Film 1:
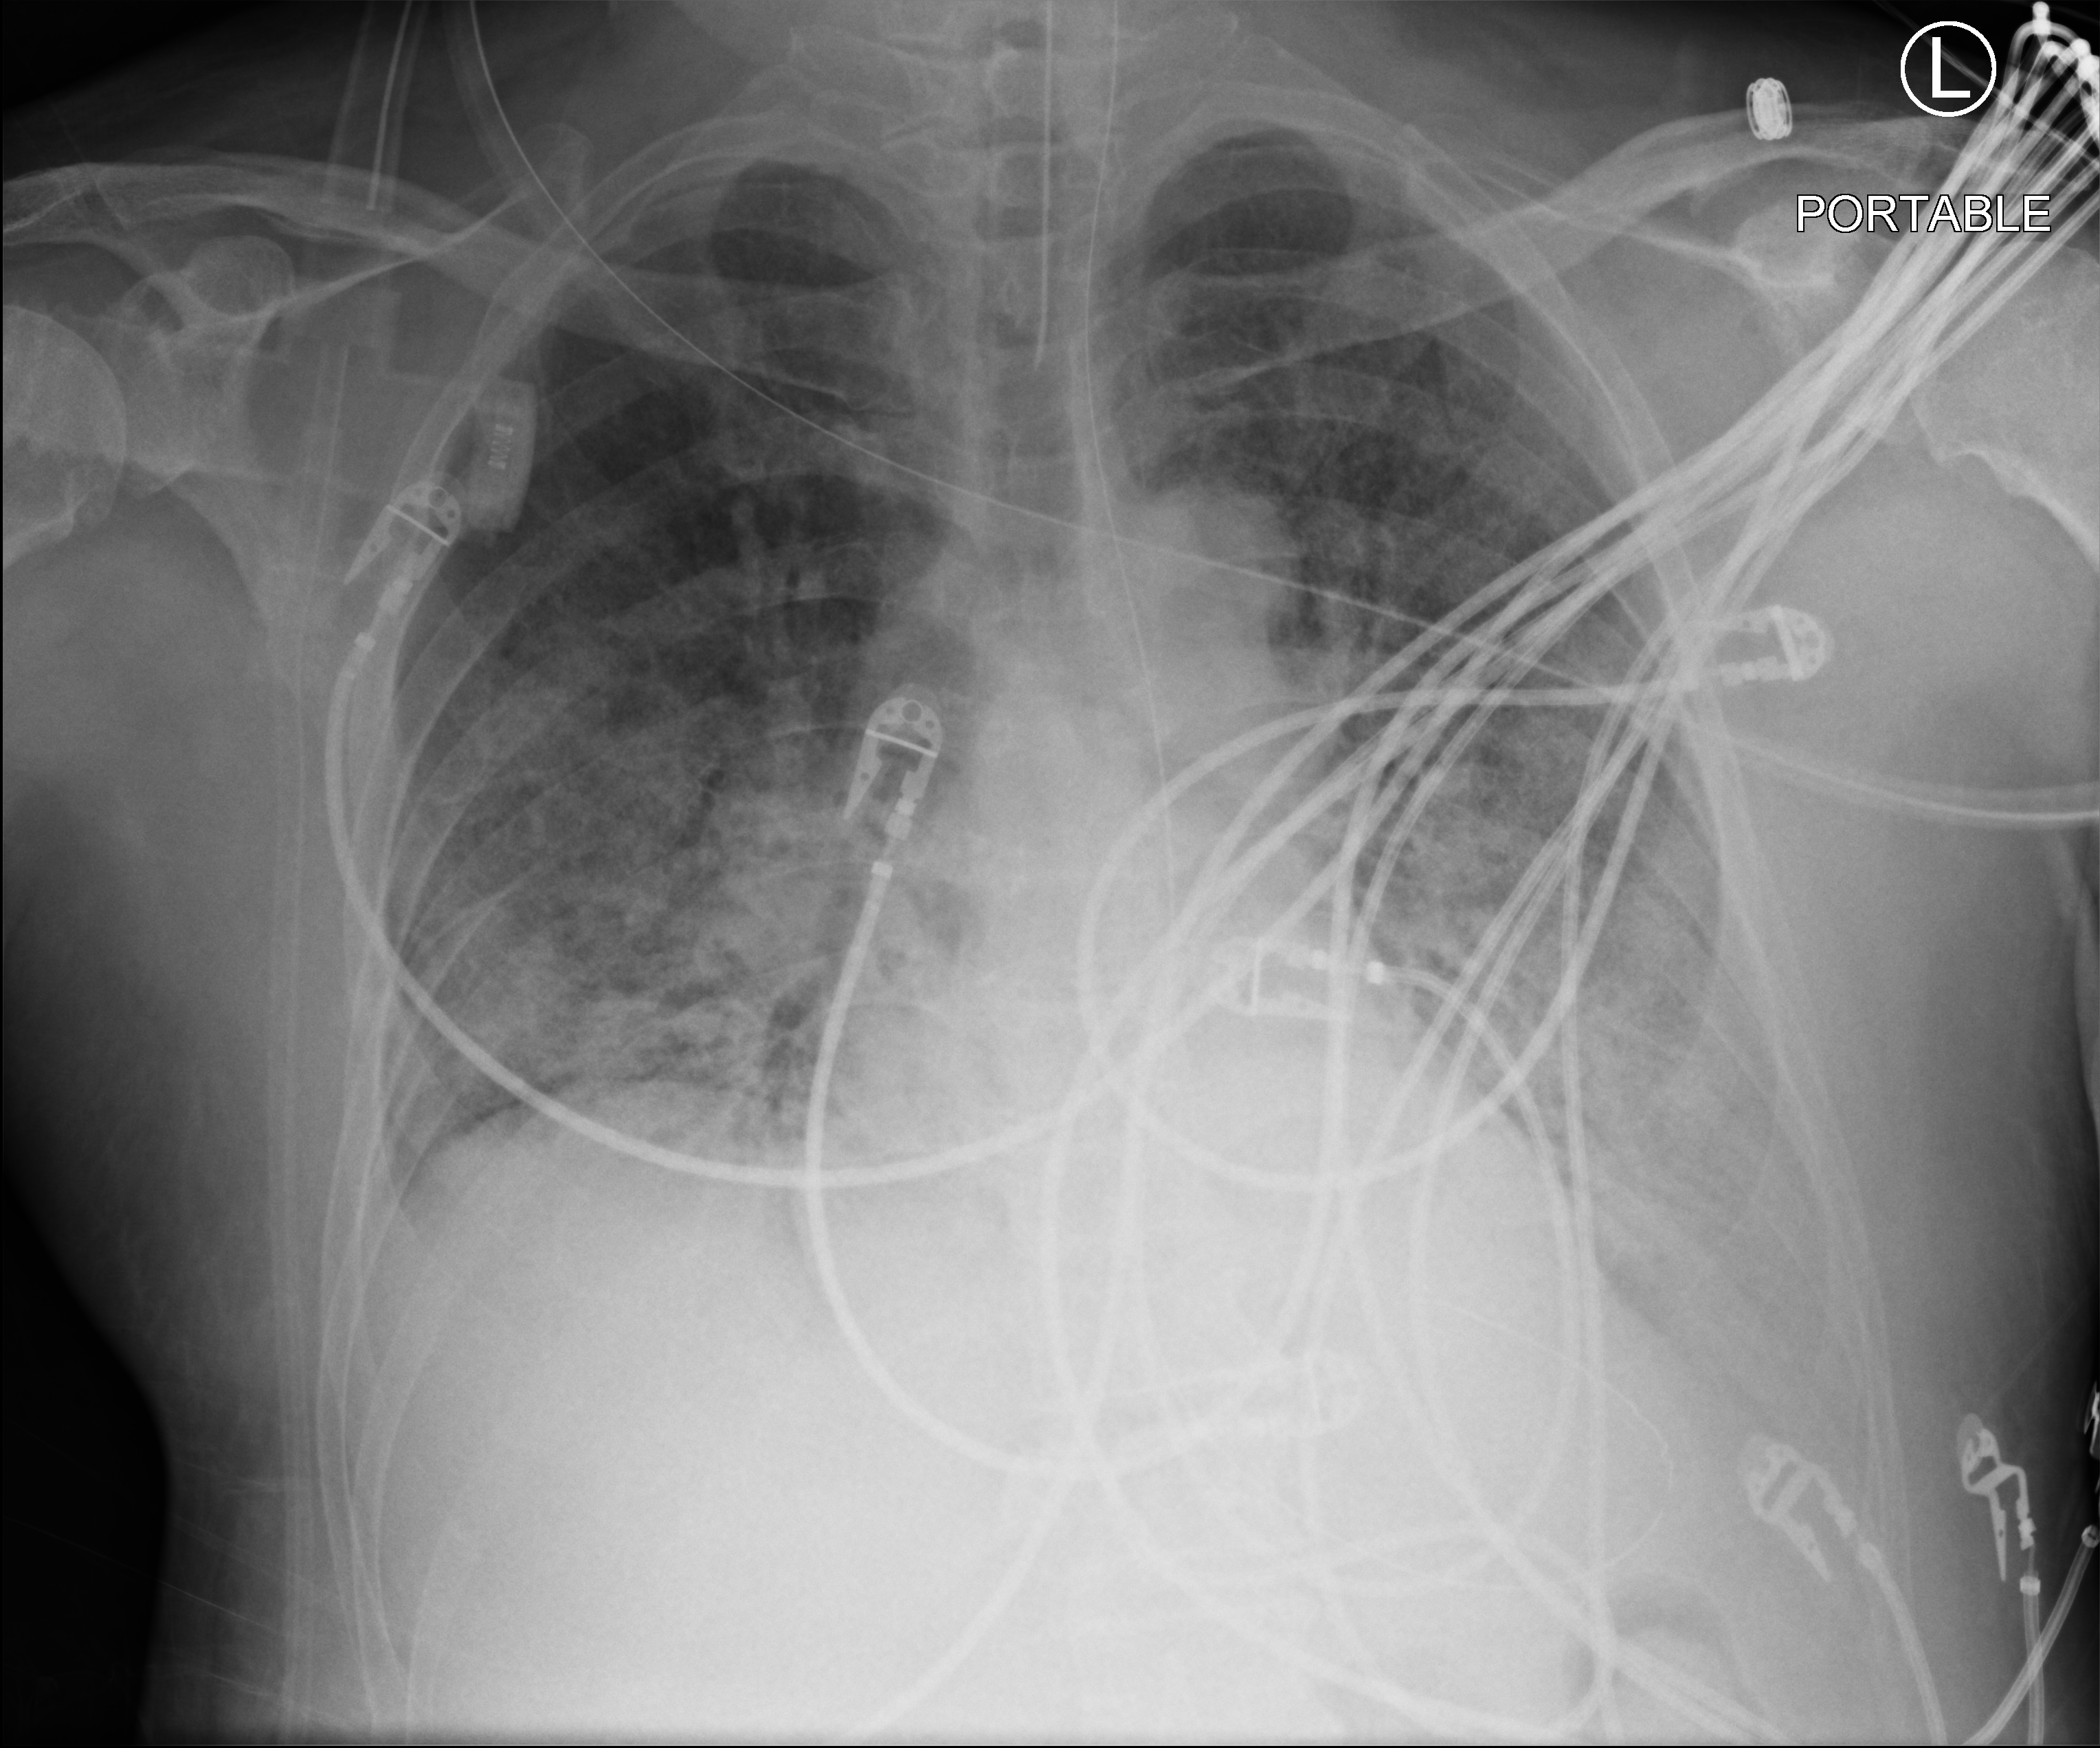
Chest X-ray, frontal view.
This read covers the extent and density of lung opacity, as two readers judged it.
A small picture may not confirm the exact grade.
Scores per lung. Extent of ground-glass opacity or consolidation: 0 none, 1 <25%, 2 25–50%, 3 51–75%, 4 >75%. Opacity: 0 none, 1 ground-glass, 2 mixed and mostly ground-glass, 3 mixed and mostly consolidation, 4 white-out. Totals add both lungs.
{"reads": [{"right_extent": 3, "right_opacity": 1, "left_extent": 3, "left_opacity": 3}, {"right_extent": 3, "right_opacity": 2, "left_extent": 3, "left_opacity": 3}]}
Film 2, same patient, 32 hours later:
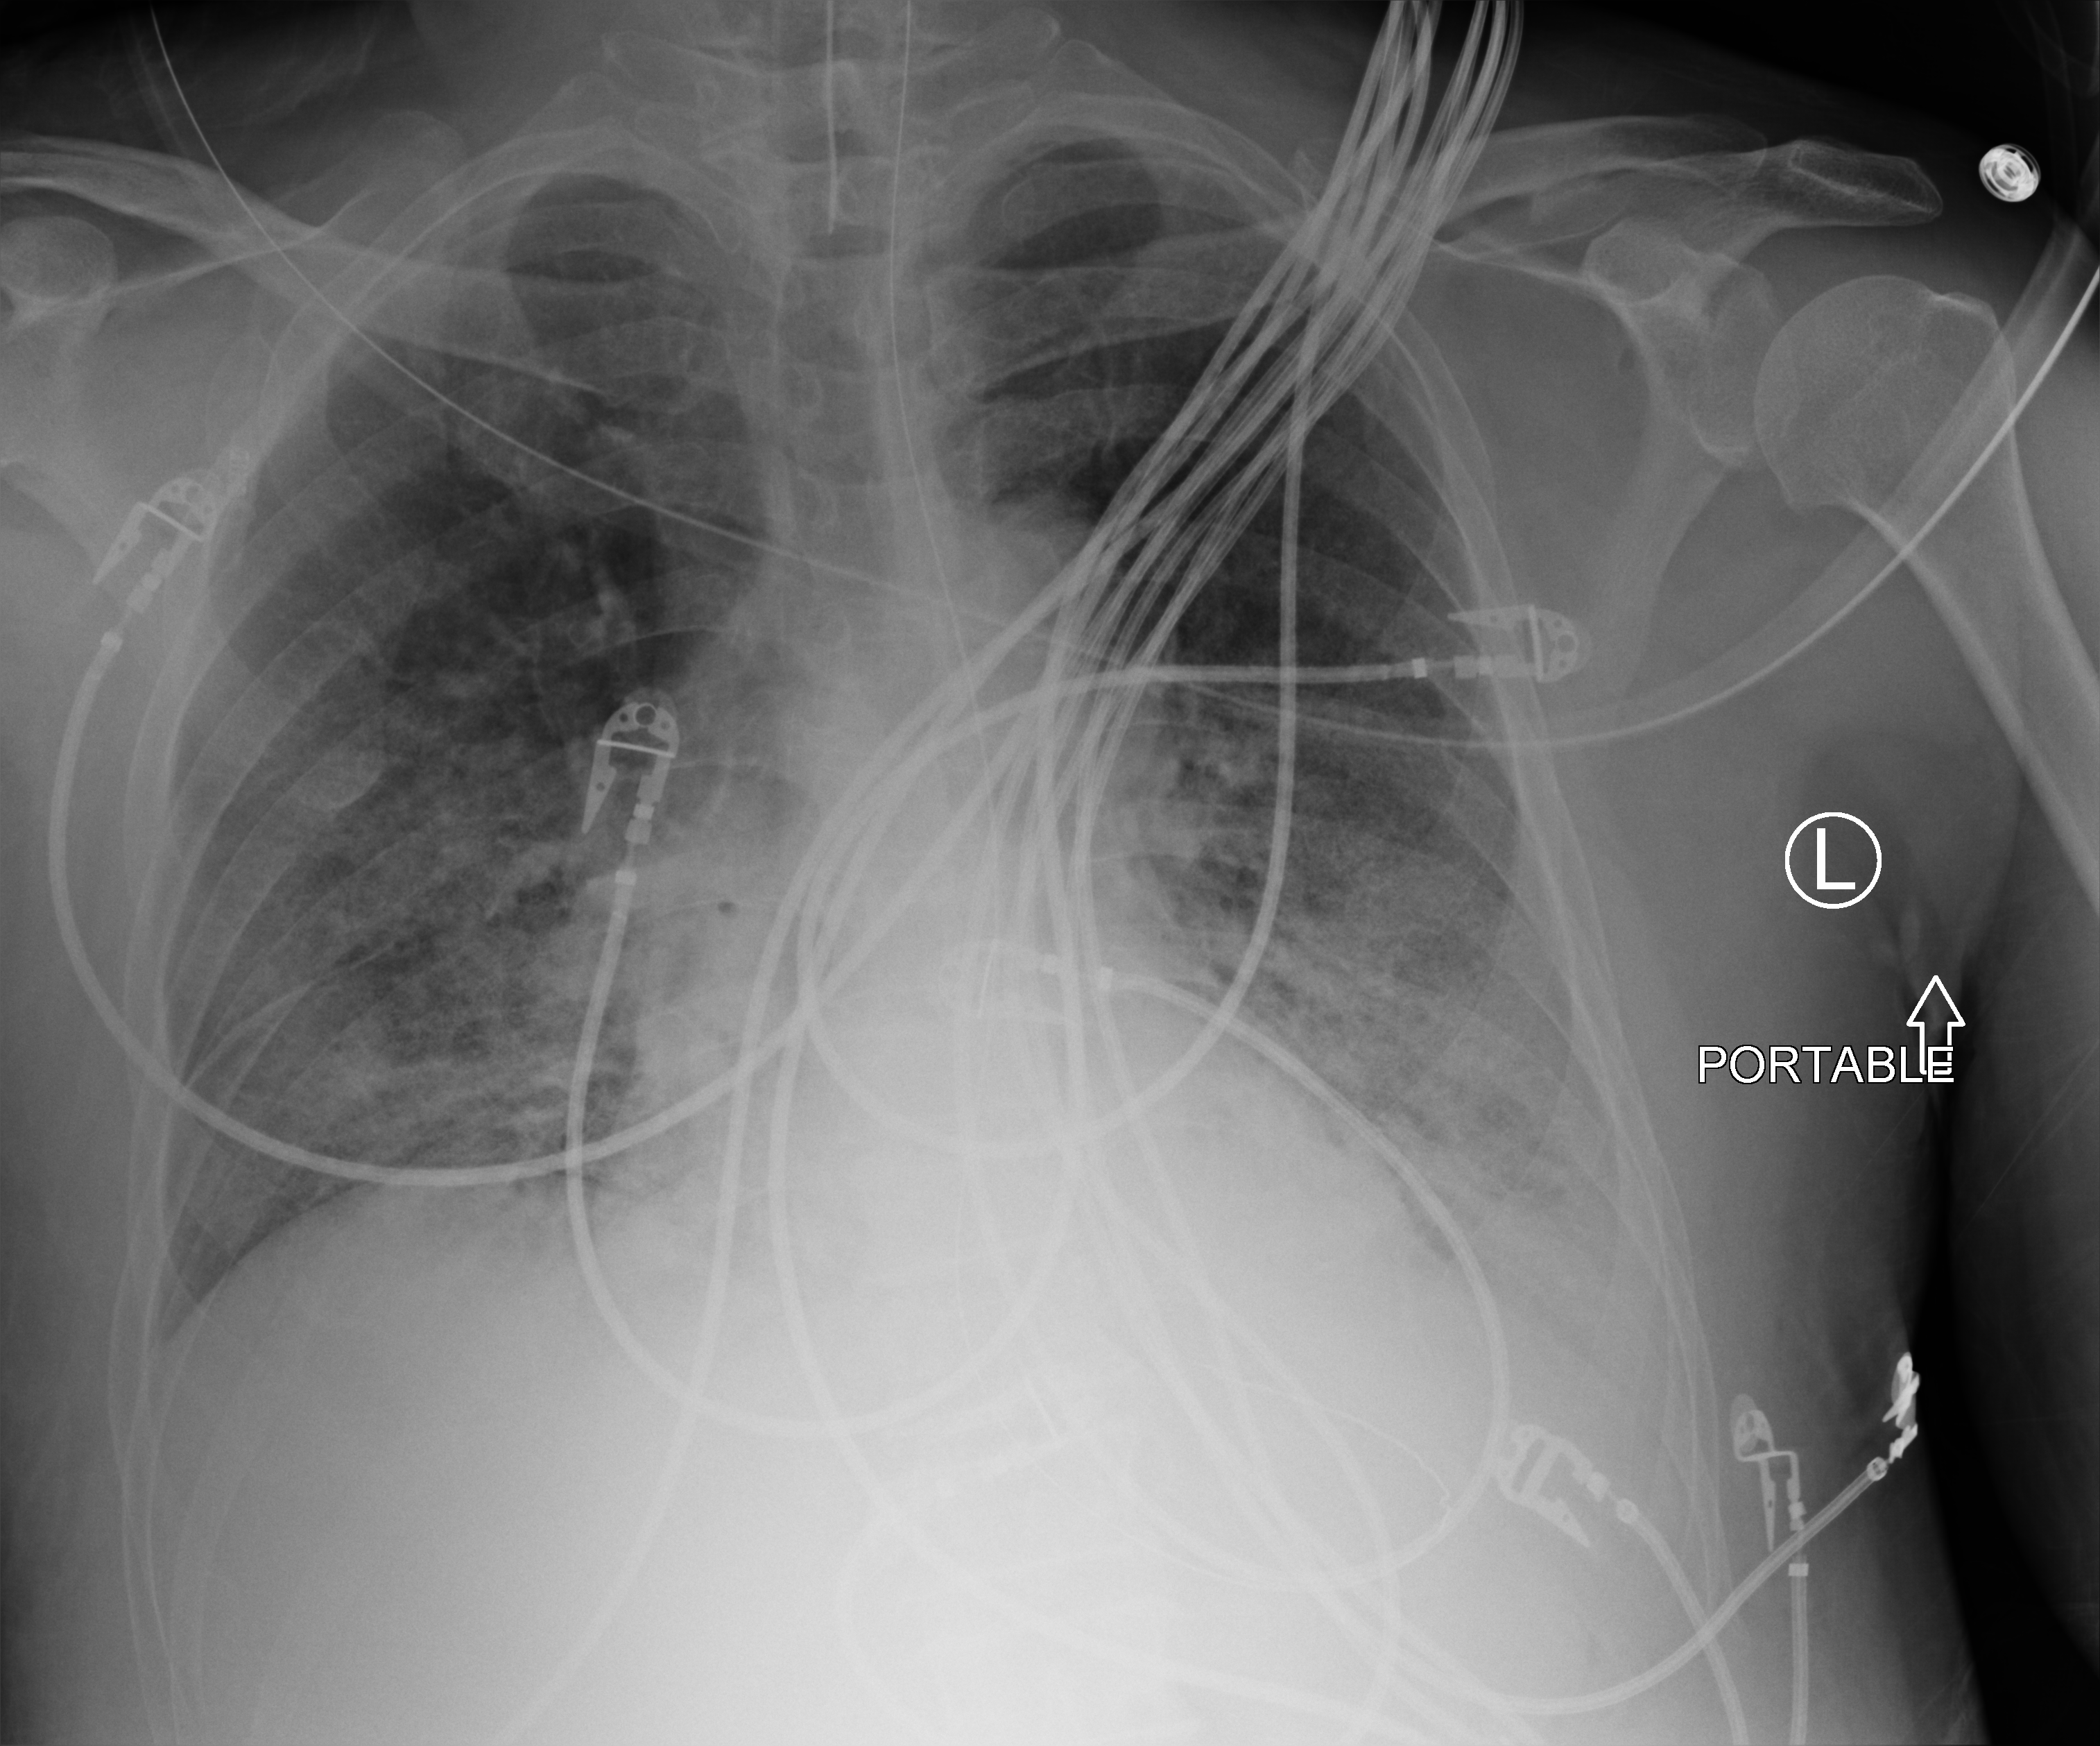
{"reads": [{"right_extent": 3, "right_opacity": 1, "left_extent": 3, "left_opacity": 1}, {"right_extent": 2, "right_opacity": 2, "left_extent": 2, "left_opacity": 2}]}
Mean total extent fell from 6 of 8 on the first film to 5 on the last.